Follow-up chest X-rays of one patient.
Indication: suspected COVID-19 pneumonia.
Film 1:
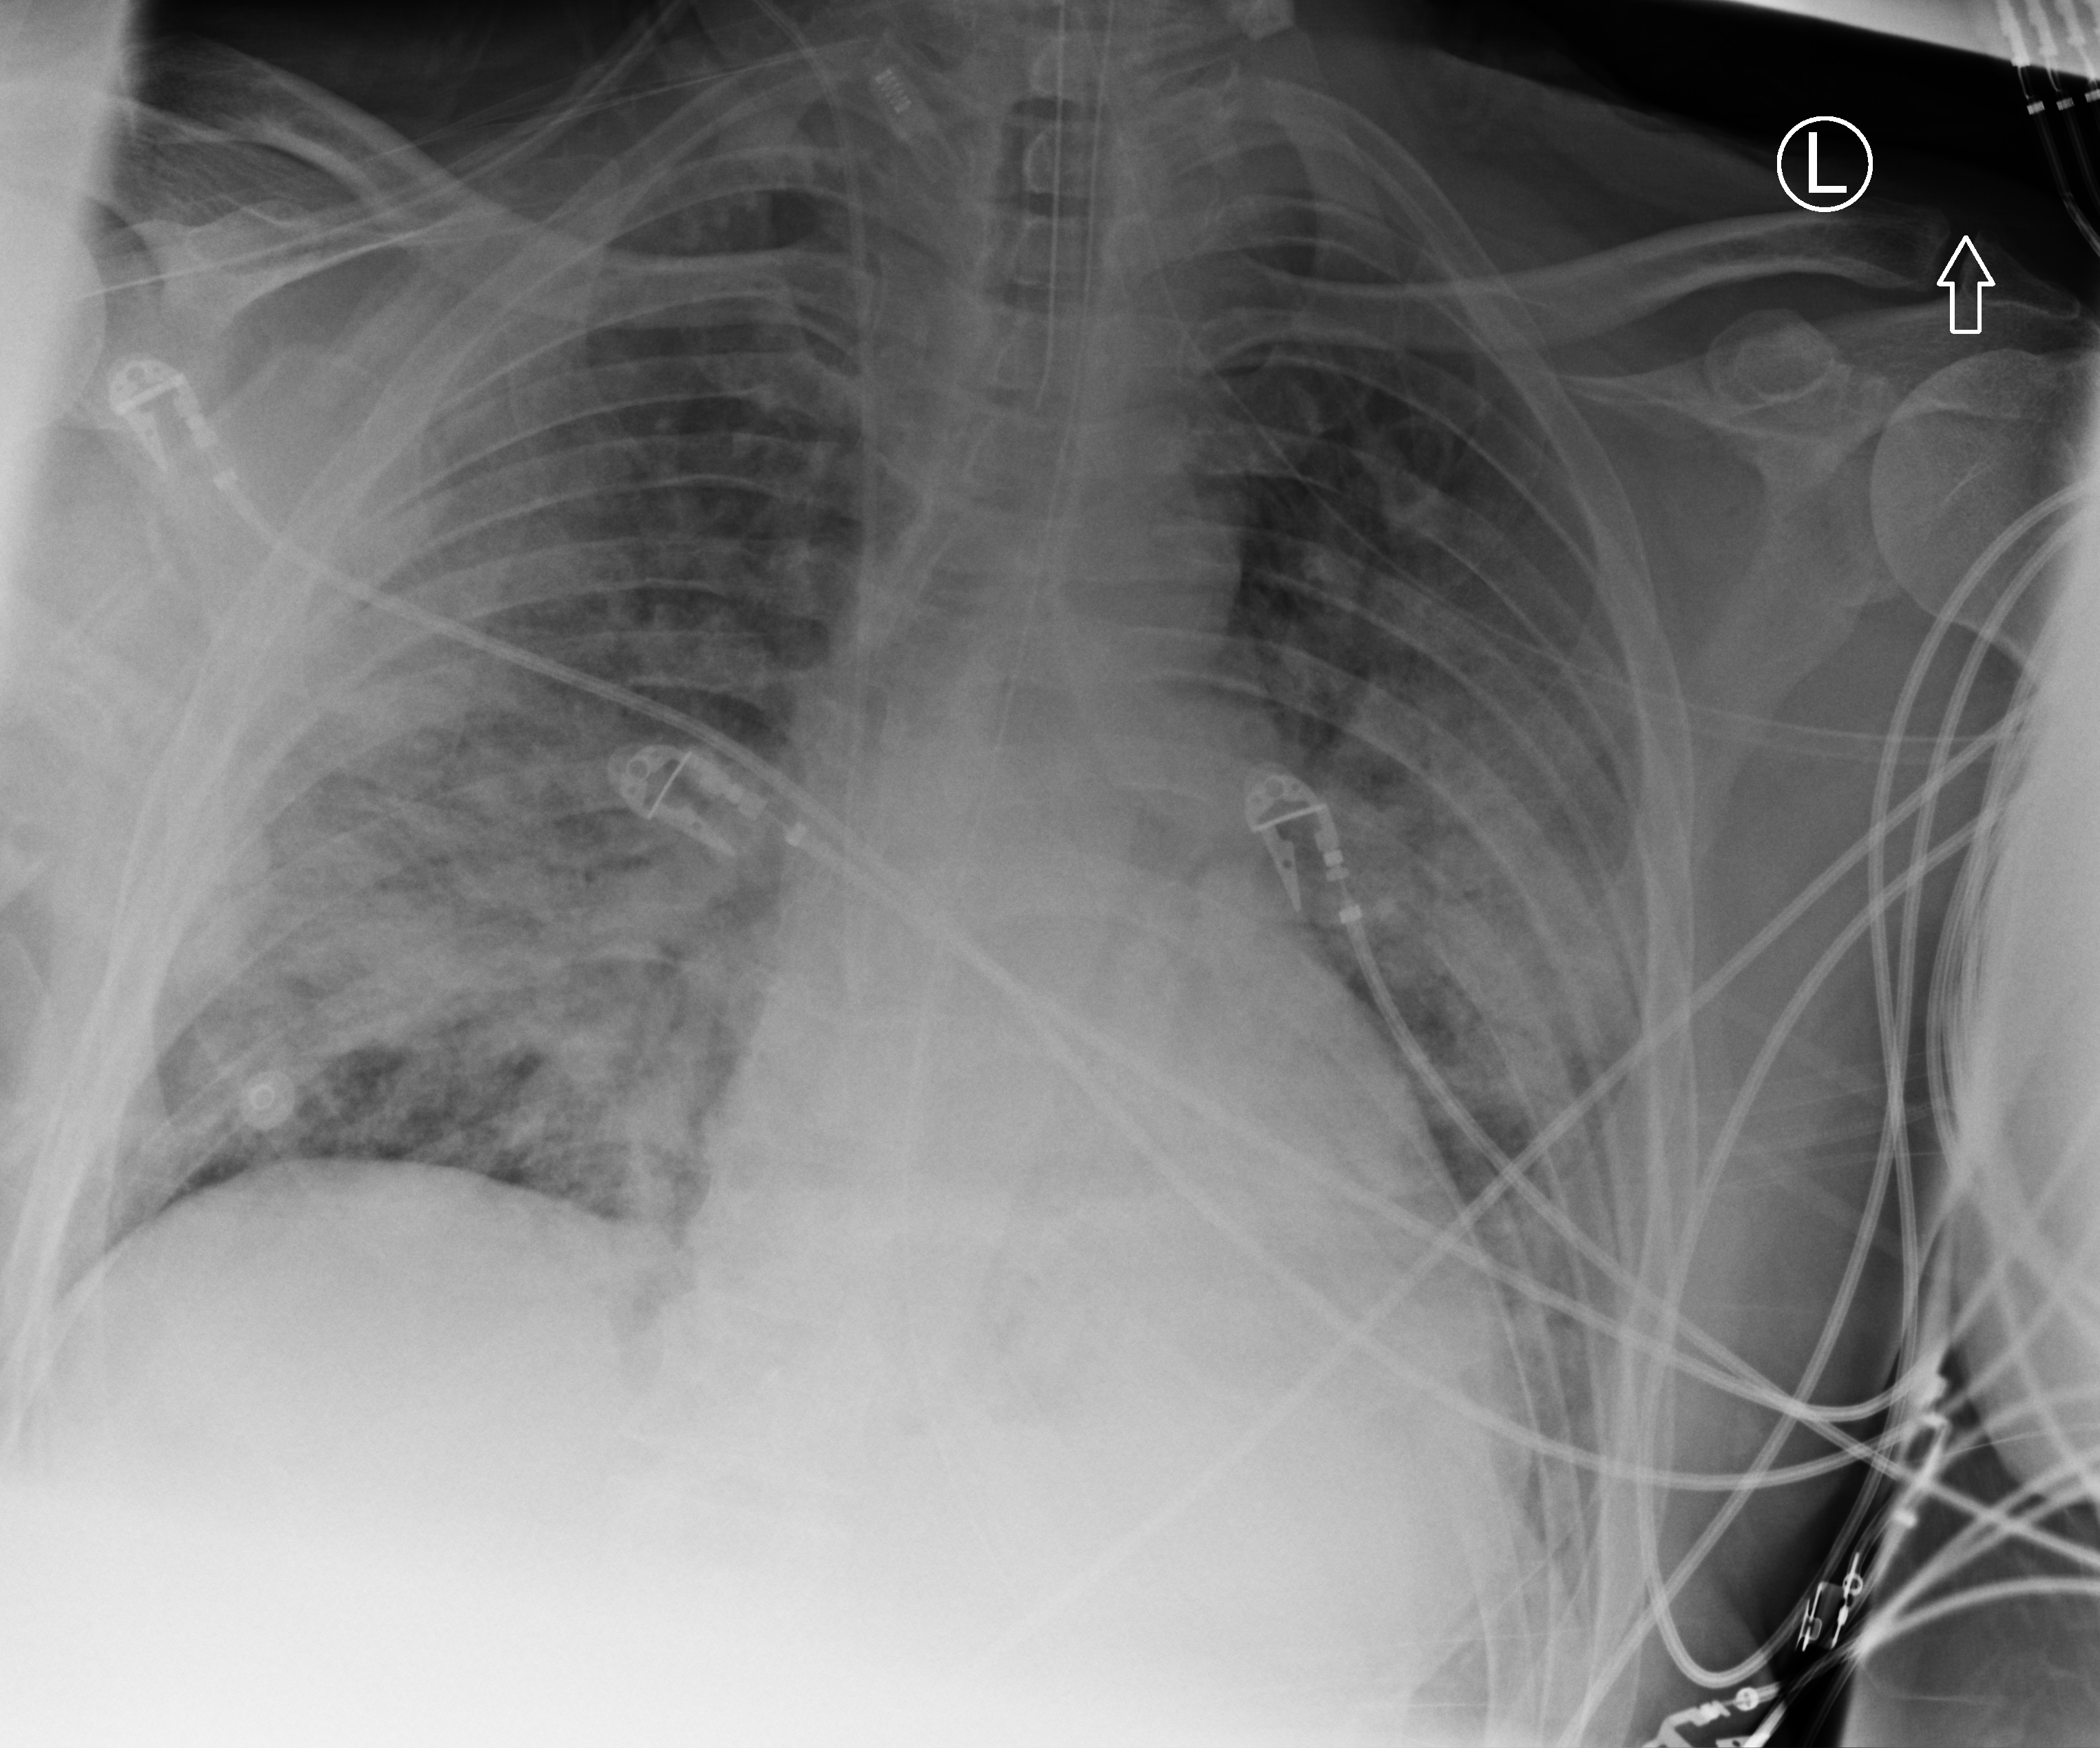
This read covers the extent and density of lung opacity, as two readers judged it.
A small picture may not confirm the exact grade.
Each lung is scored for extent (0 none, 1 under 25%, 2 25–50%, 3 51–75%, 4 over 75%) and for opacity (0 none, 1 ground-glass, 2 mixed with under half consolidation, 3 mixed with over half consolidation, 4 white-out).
Reader 1: extent right 3, left 3 (total 6); opacity right 3, left 3 (total 6).
Reader 2: extent right 3, left 3 (total 6); opacity right 3, left 3 (total 6).
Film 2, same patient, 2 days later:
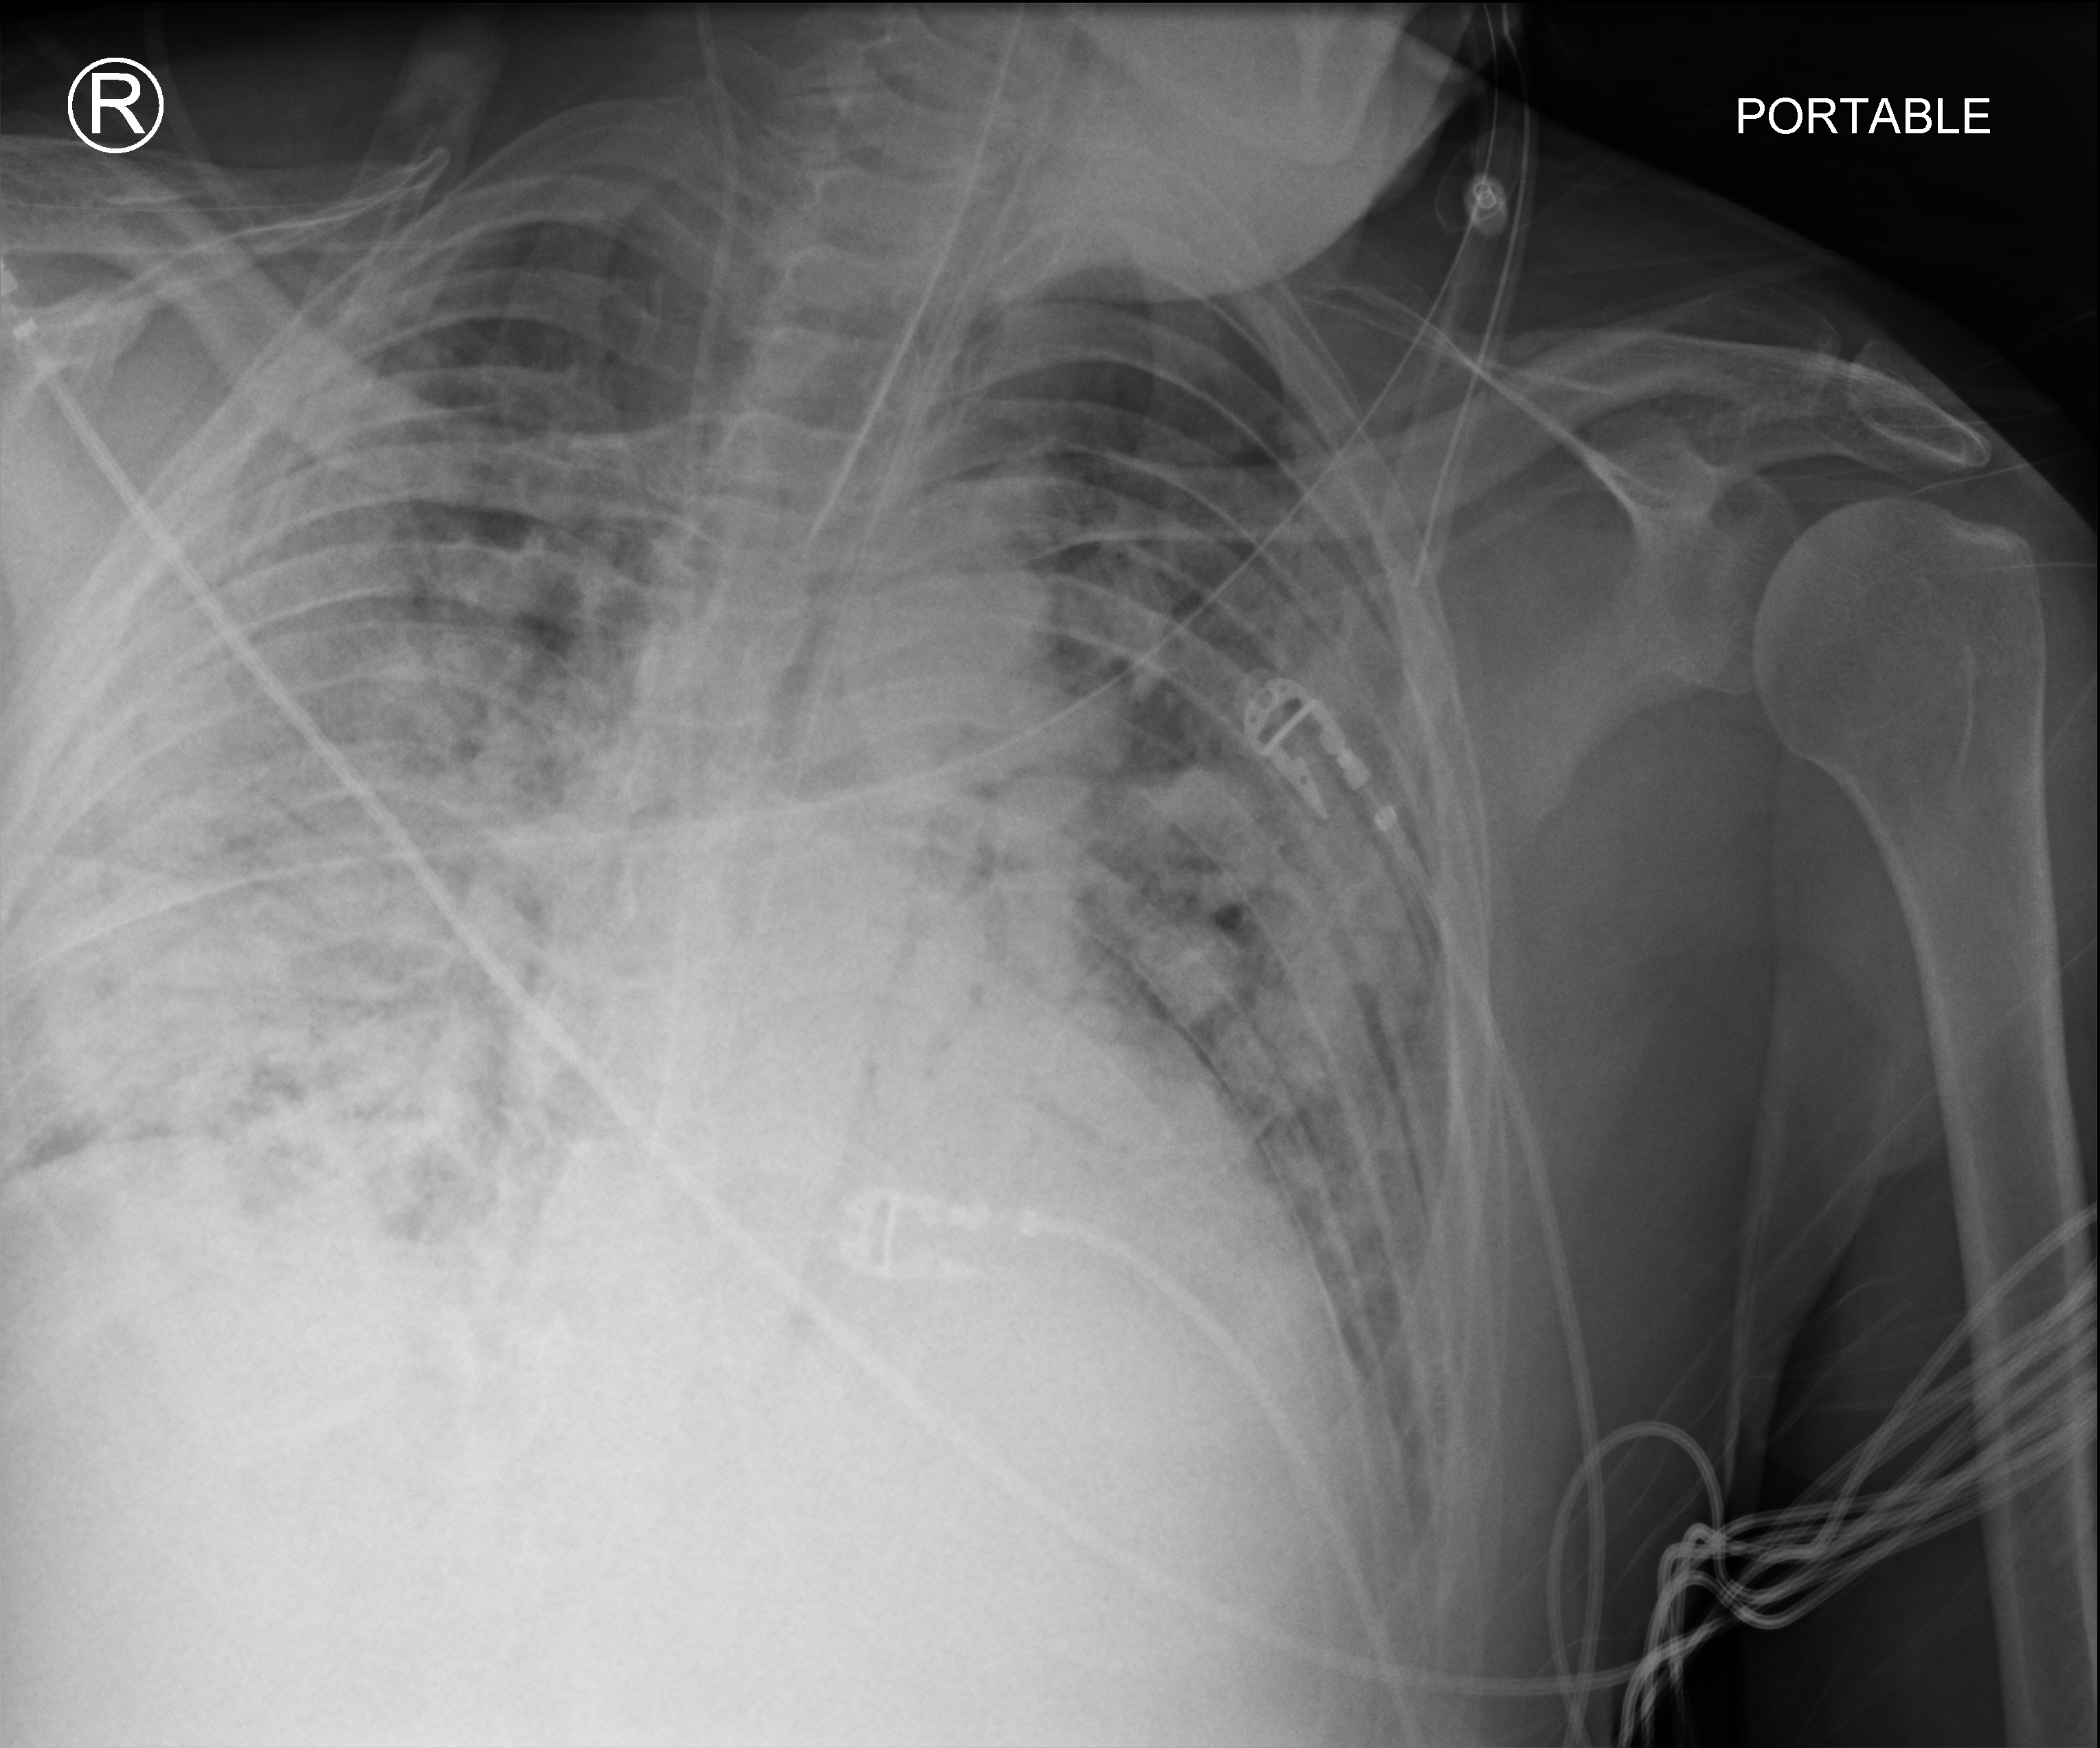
Reader 1: extent right 4, left 3 (total 7); opacity right 3, left 3 (total 6).
Reader 2: extent right 3, left 3 (total 6); opacity right 3, left 3 (total 6).
Mean total extent rose from 6 of 8 on the first film to 6.5 on the last.